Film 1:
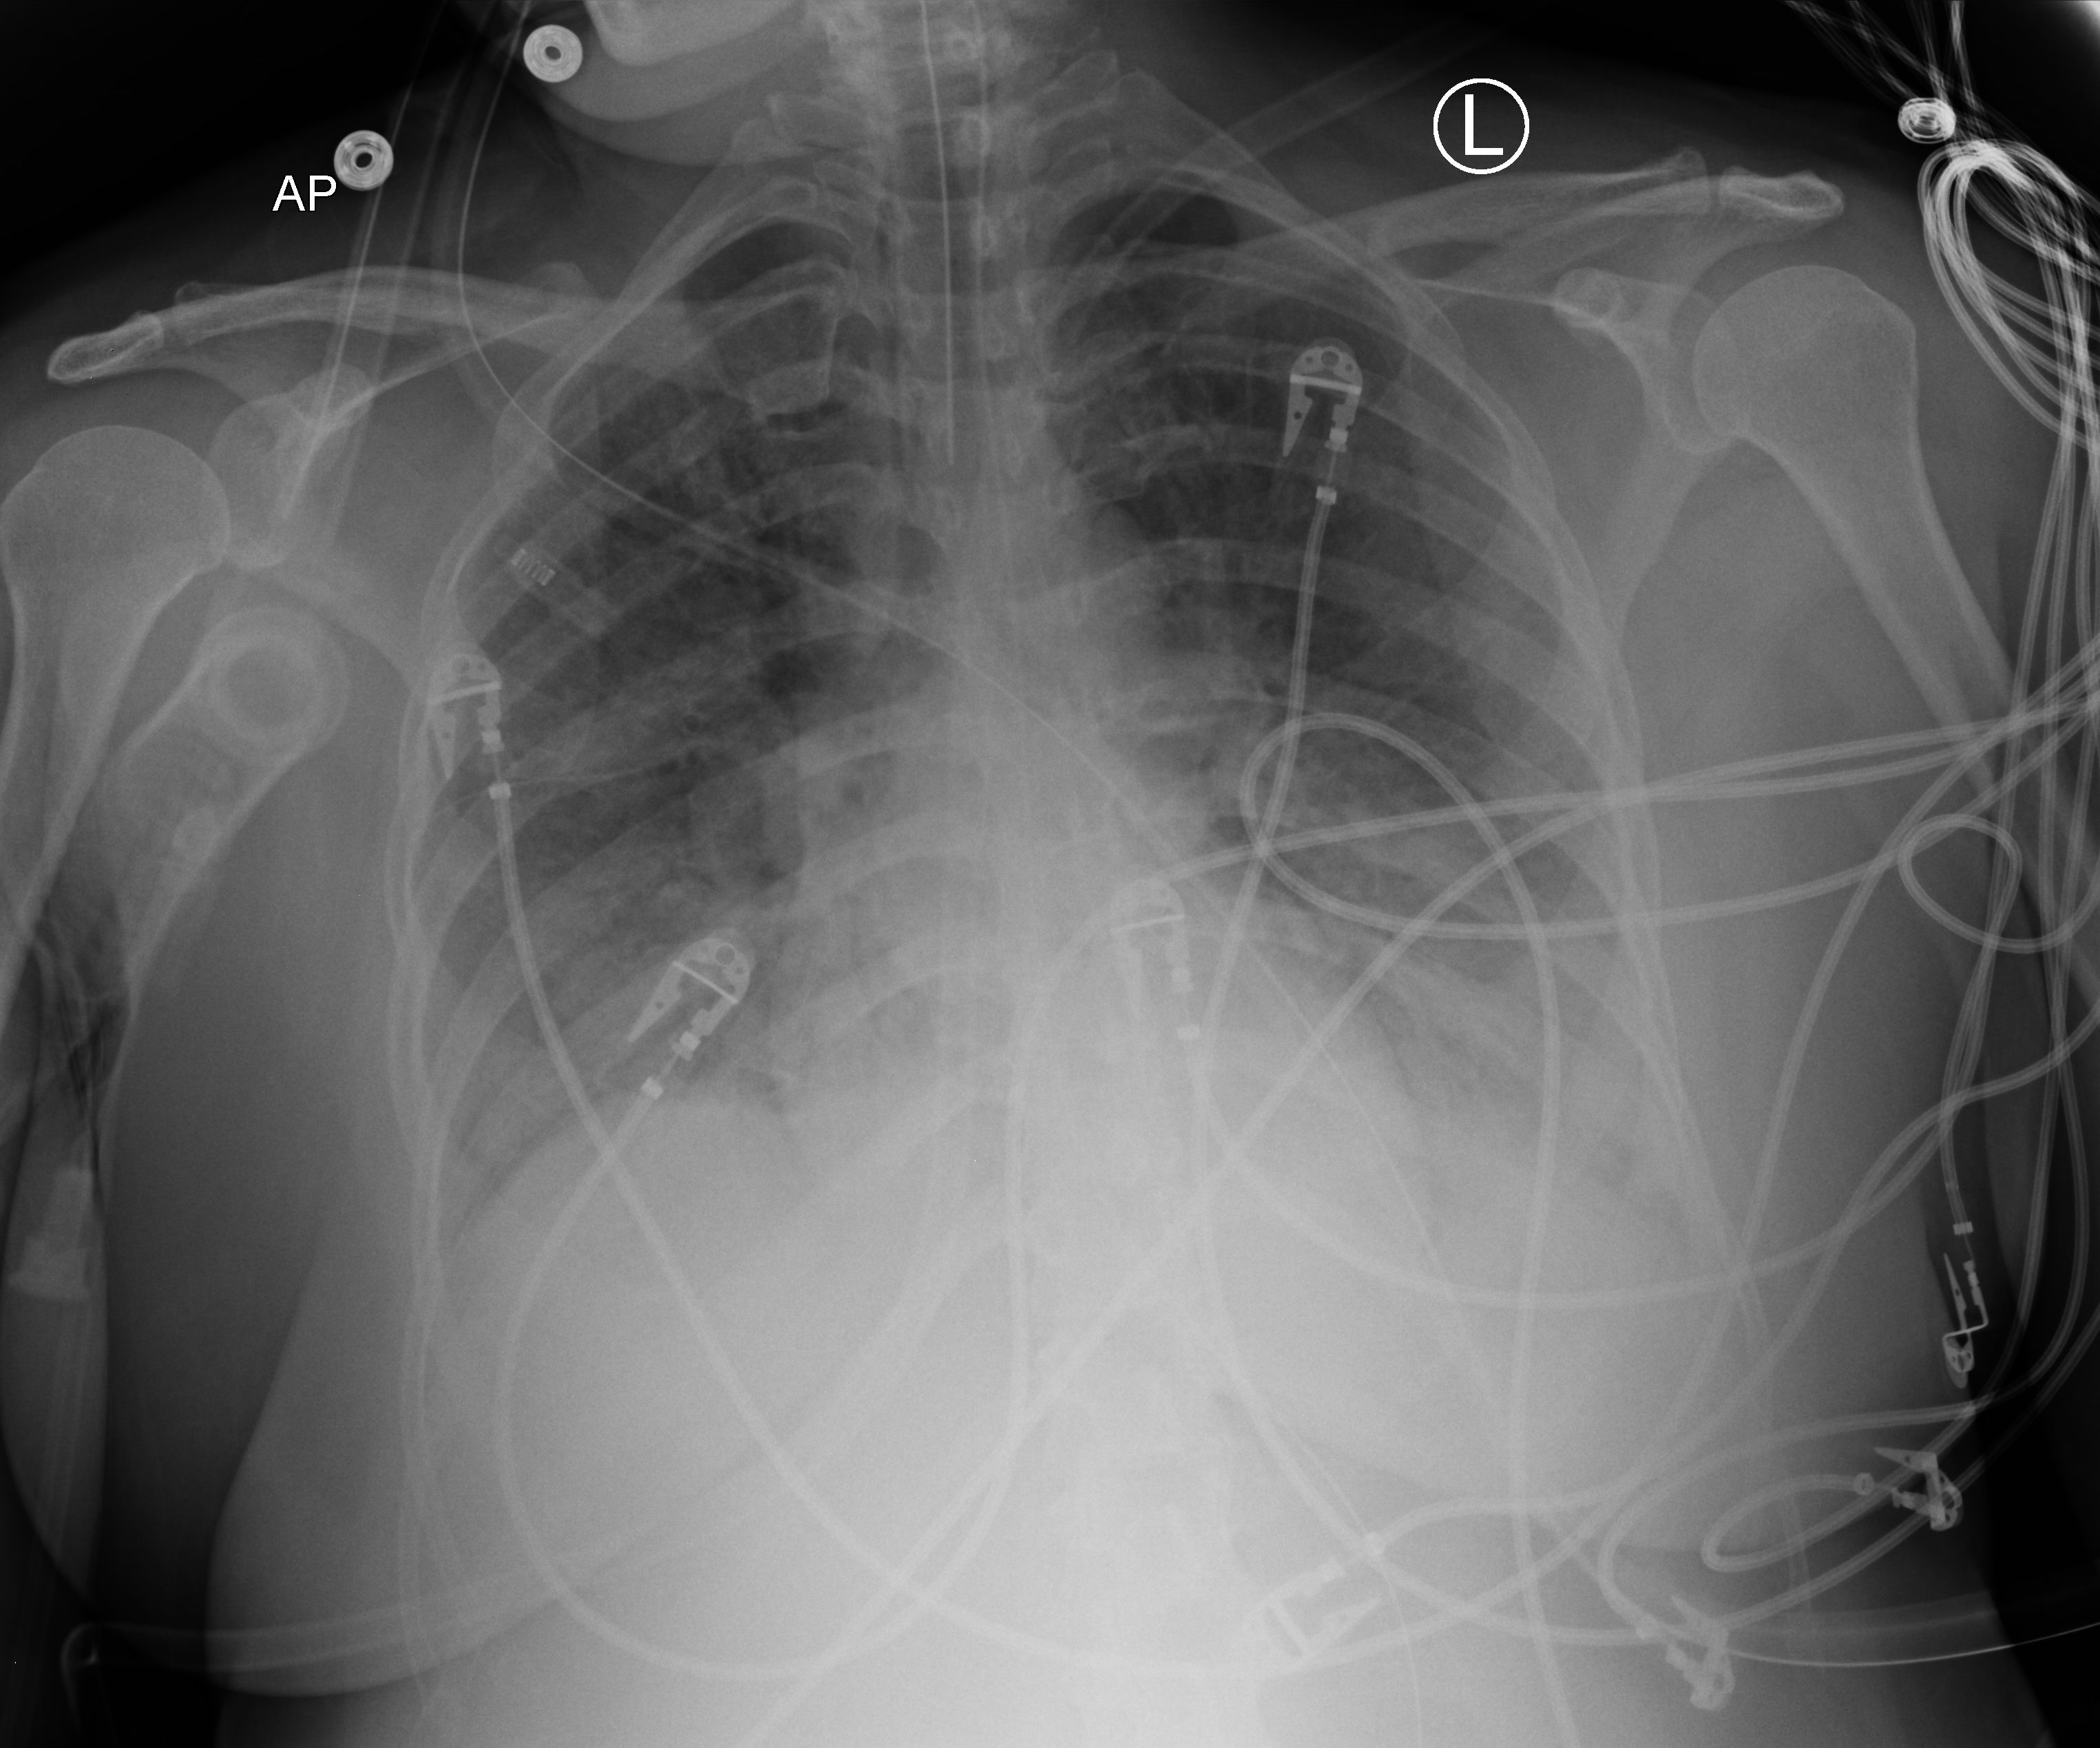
Frontal chest radiograph.
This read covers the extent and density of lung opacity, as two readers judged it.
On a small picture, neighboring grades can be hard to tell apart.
Right lung: mixed opacity, mostly ground-glass, involving over 75%. Left lung: mixed opacity, mostly ground-glass, involving over 75%.
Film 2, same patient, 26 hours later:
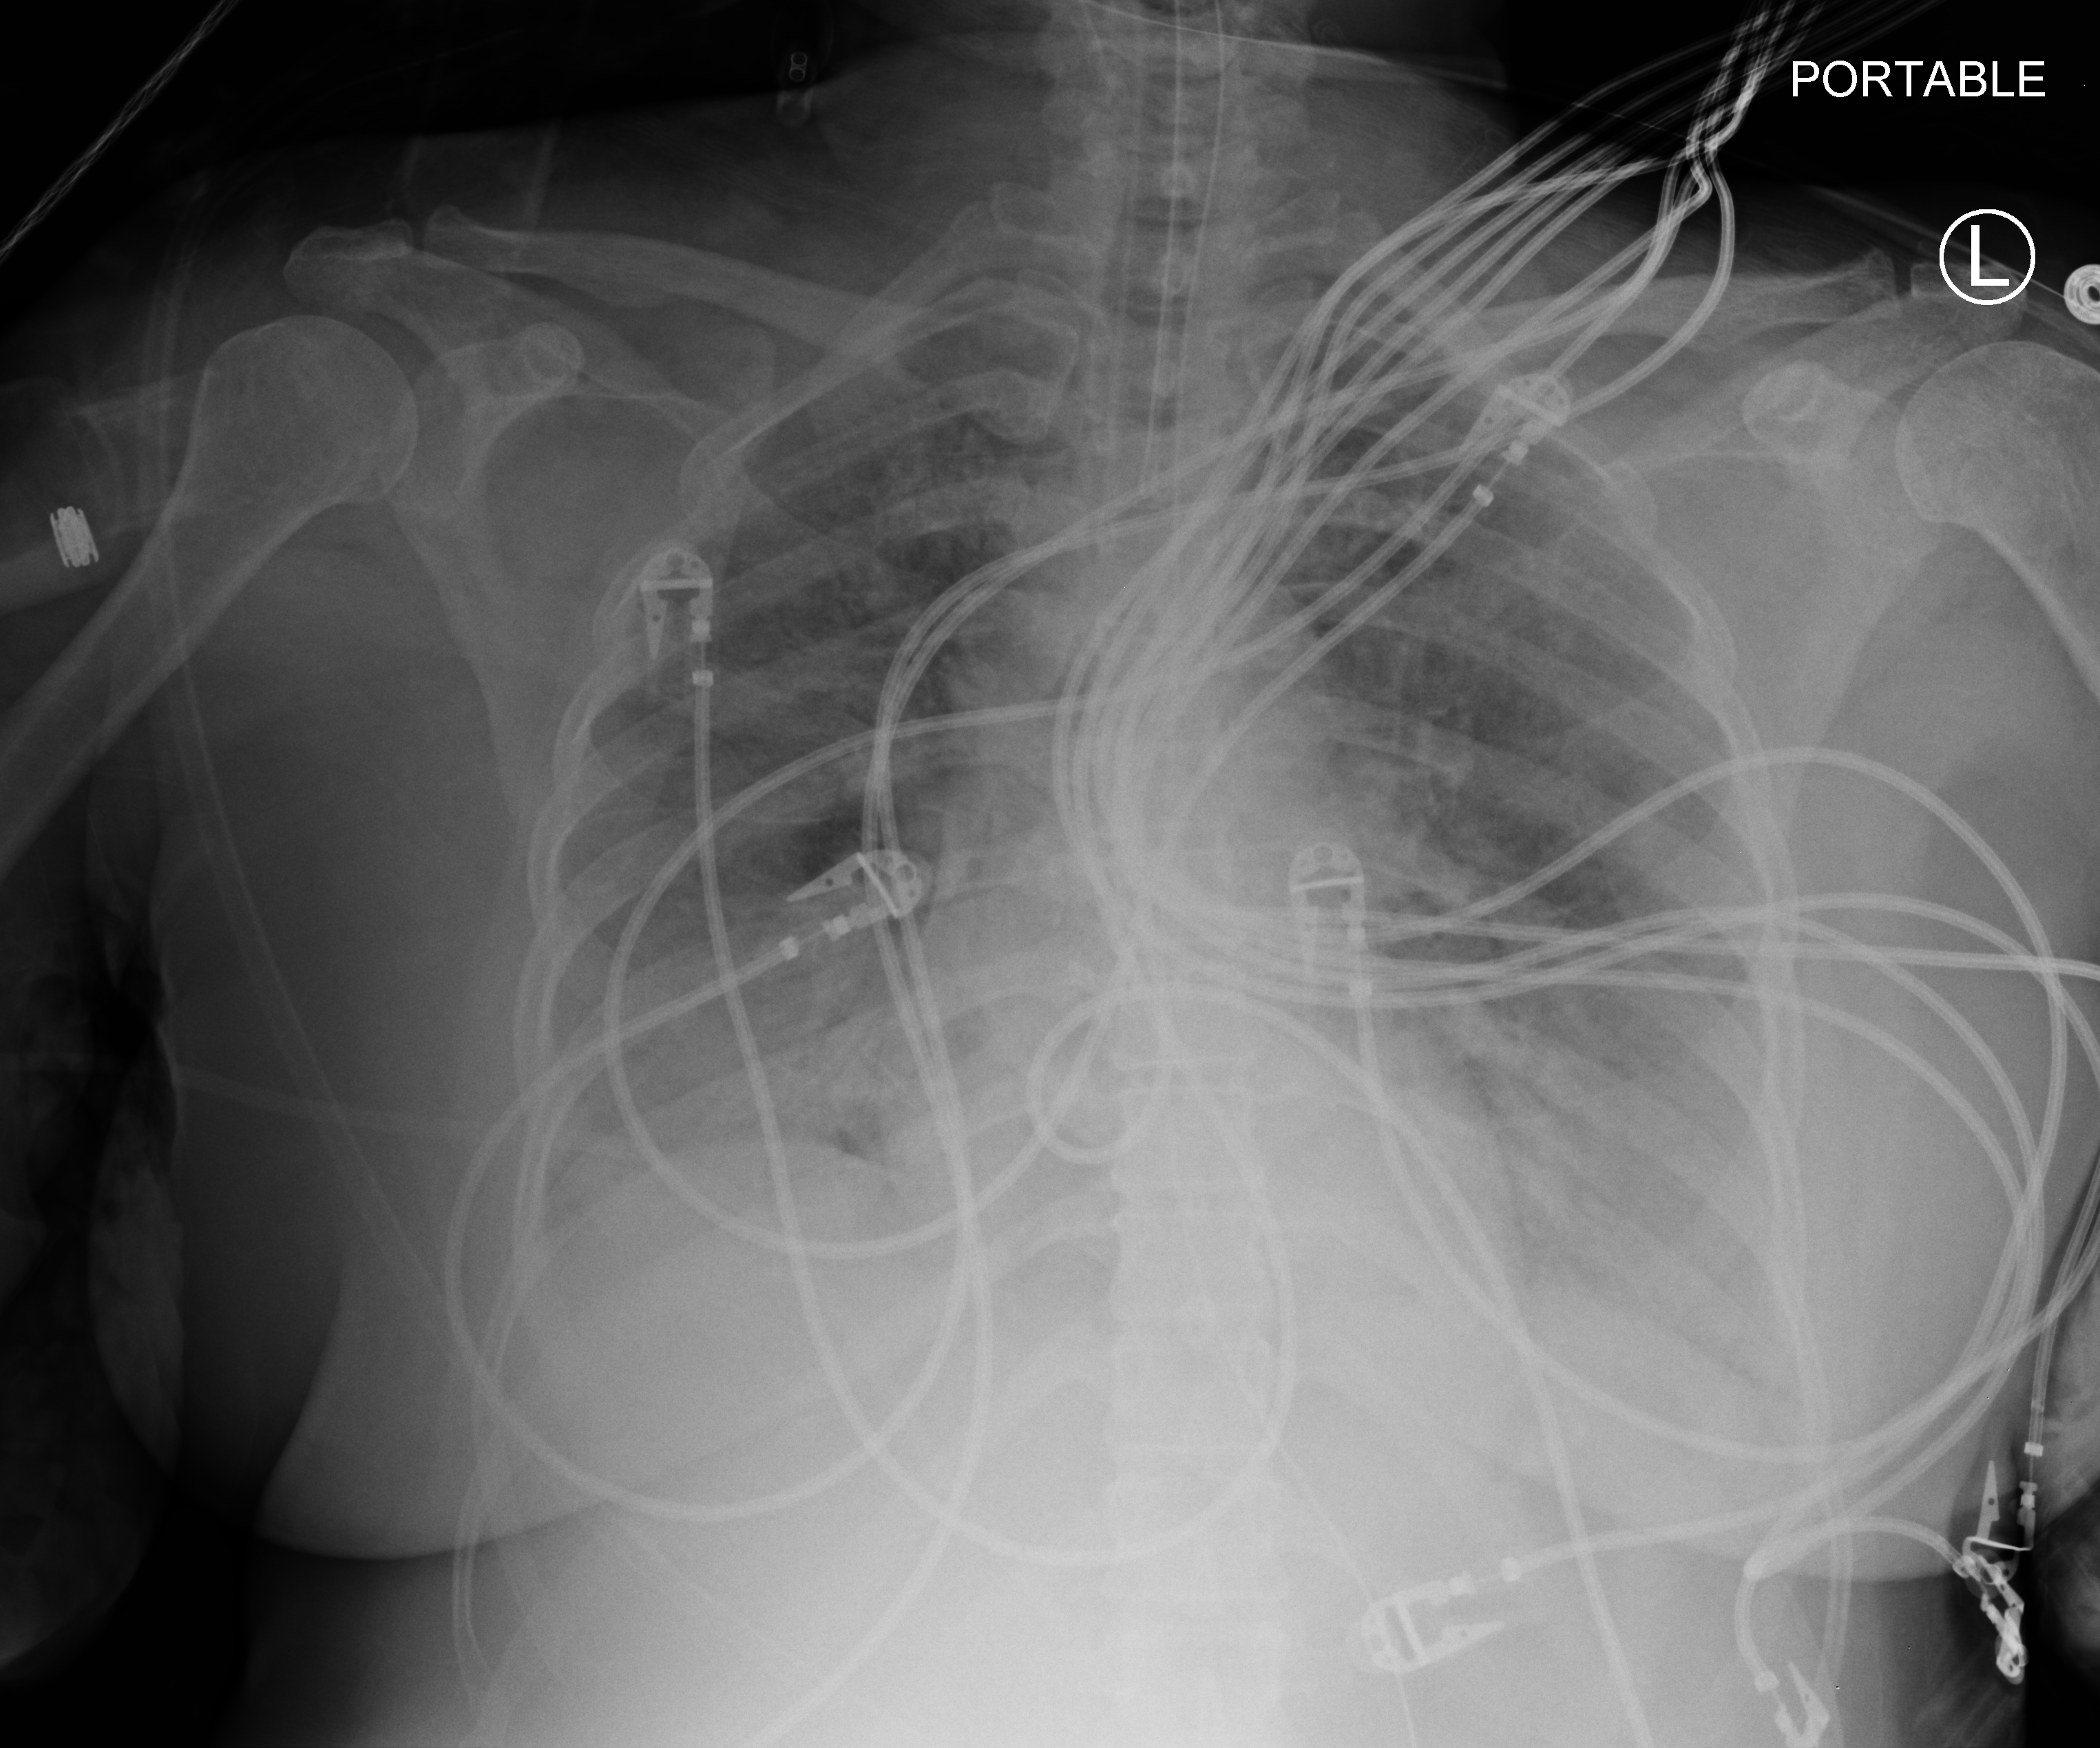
Right lung: mixed opacity, mostly ground-glass, involving over 75%. Left lung: mixed opacity, mostly ground-glass, involving over 75%.
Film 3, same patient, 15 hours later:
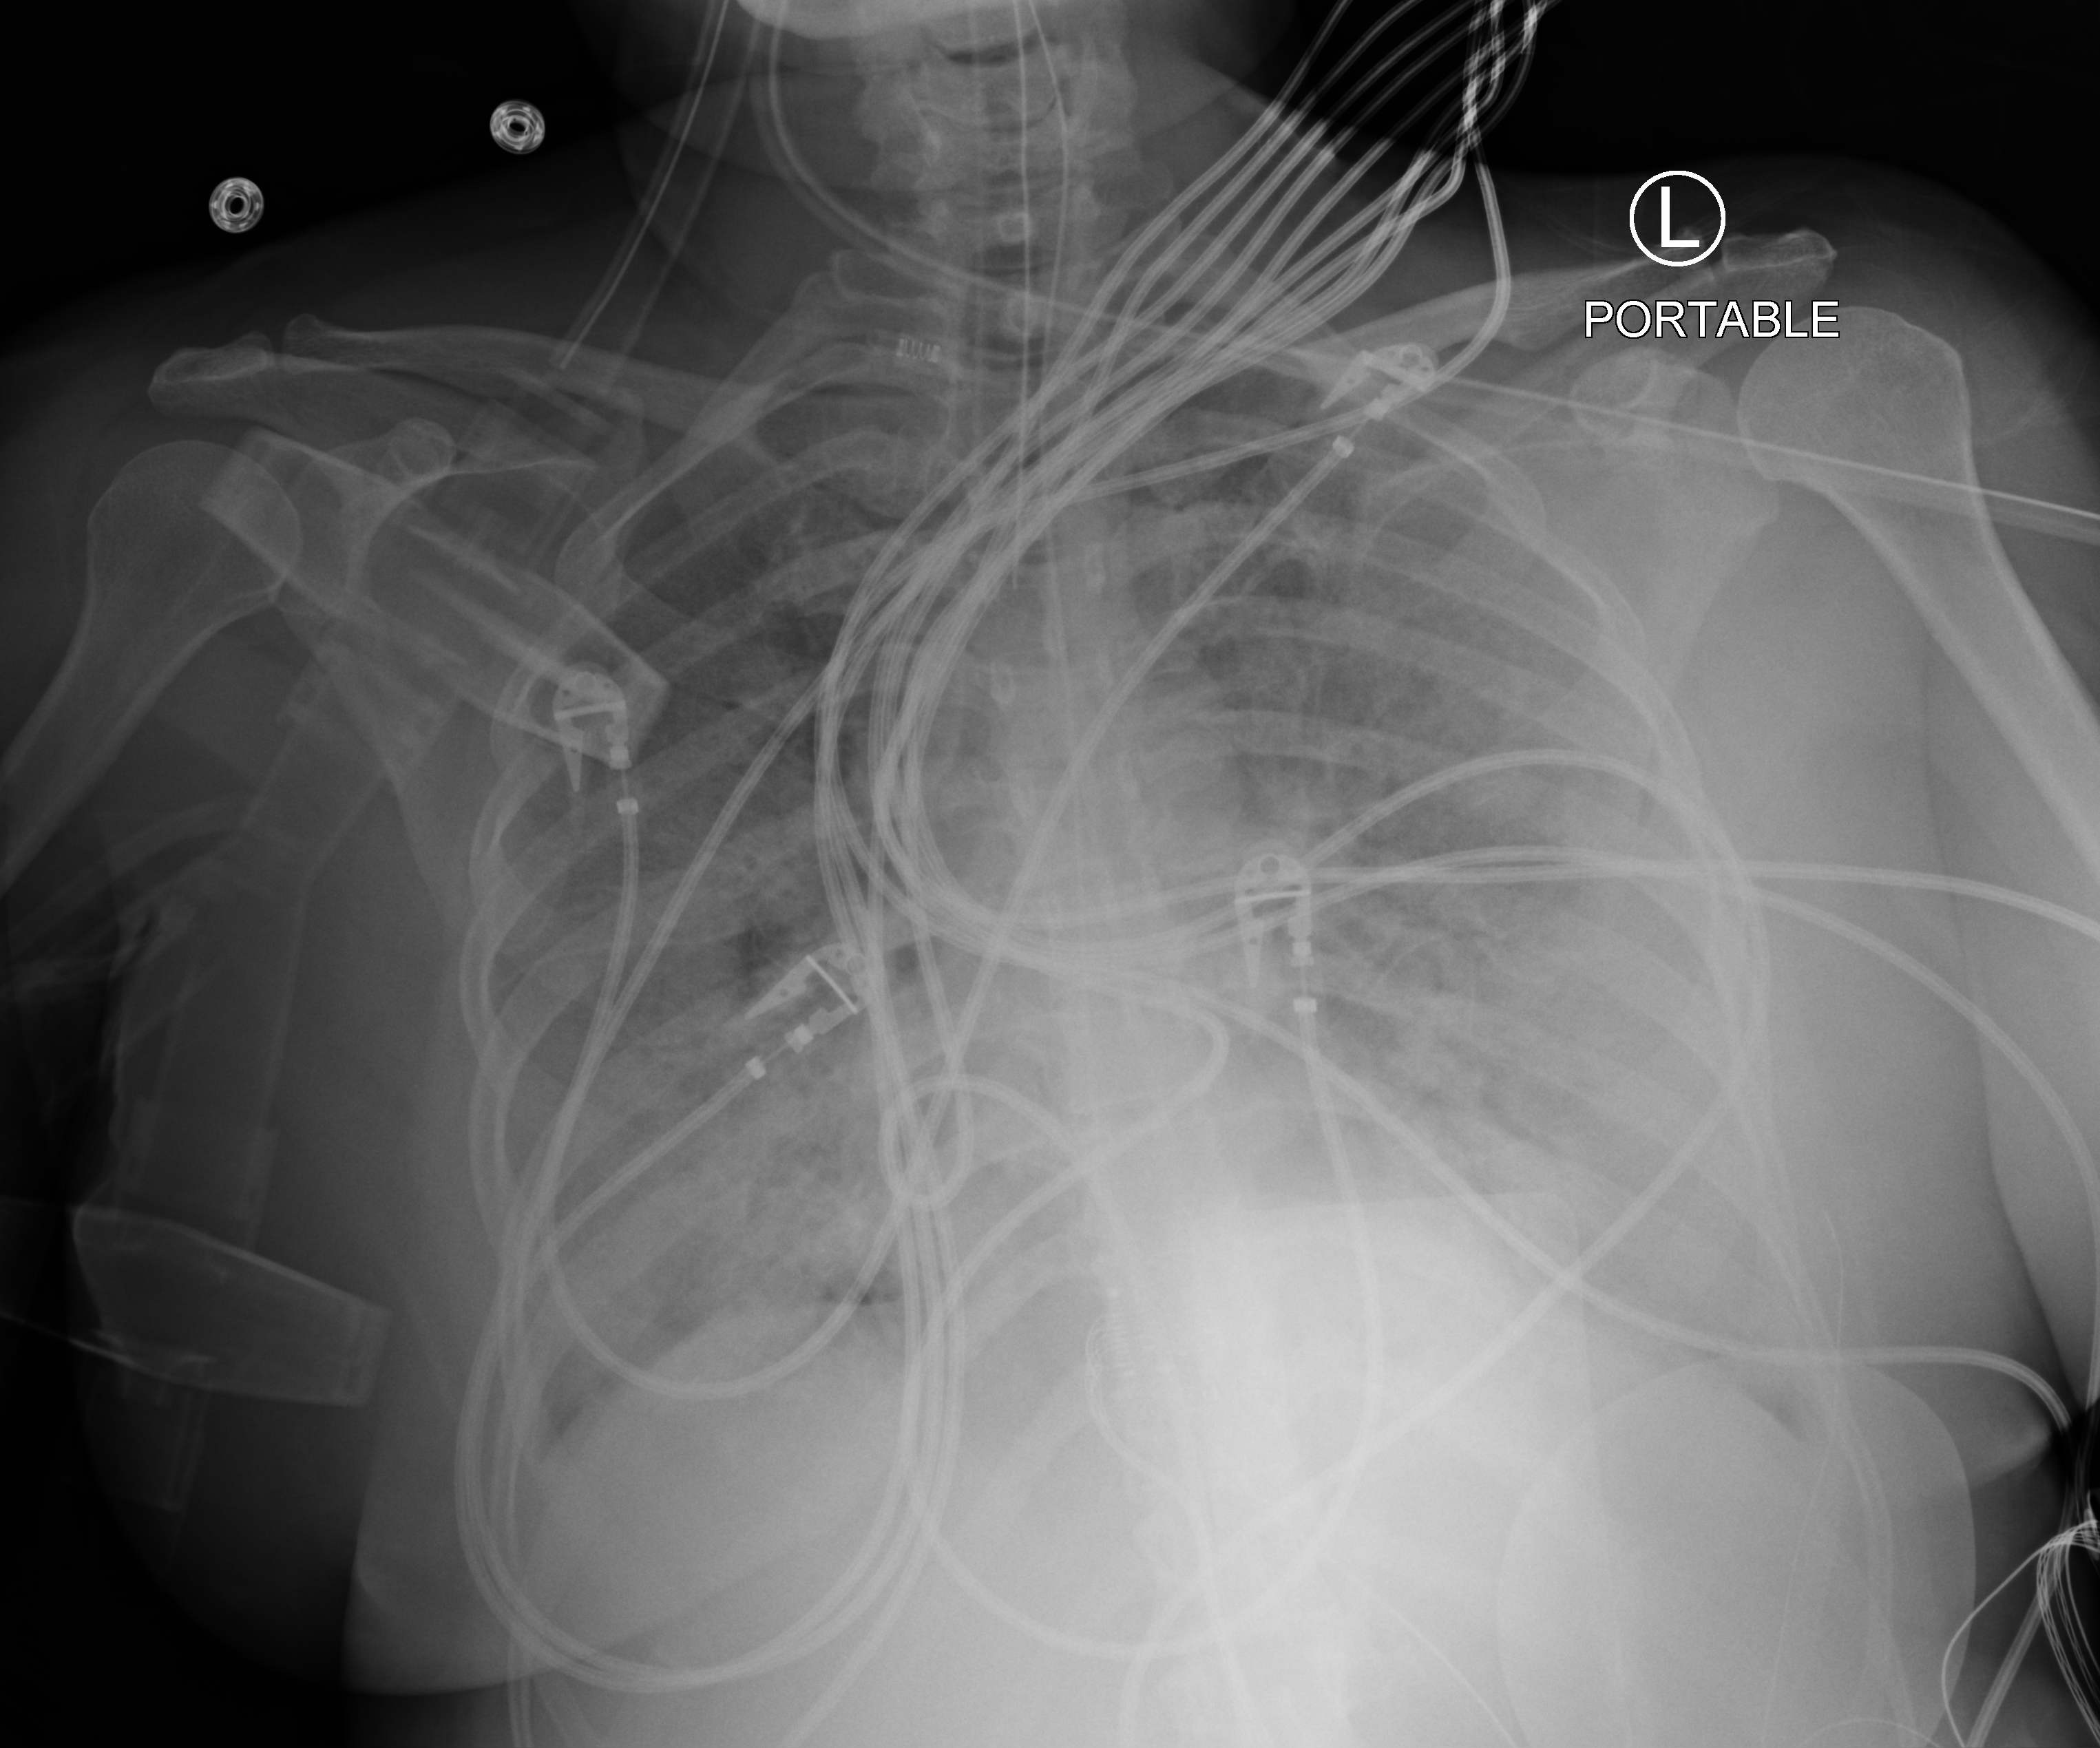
Right lung: mixed opacity, mostly consolidation, involving over 75%. Left lung: mixed opacity, mostly consolidation, involving over 75%.
The first and last films have the same mean total extent, 8 of 8.